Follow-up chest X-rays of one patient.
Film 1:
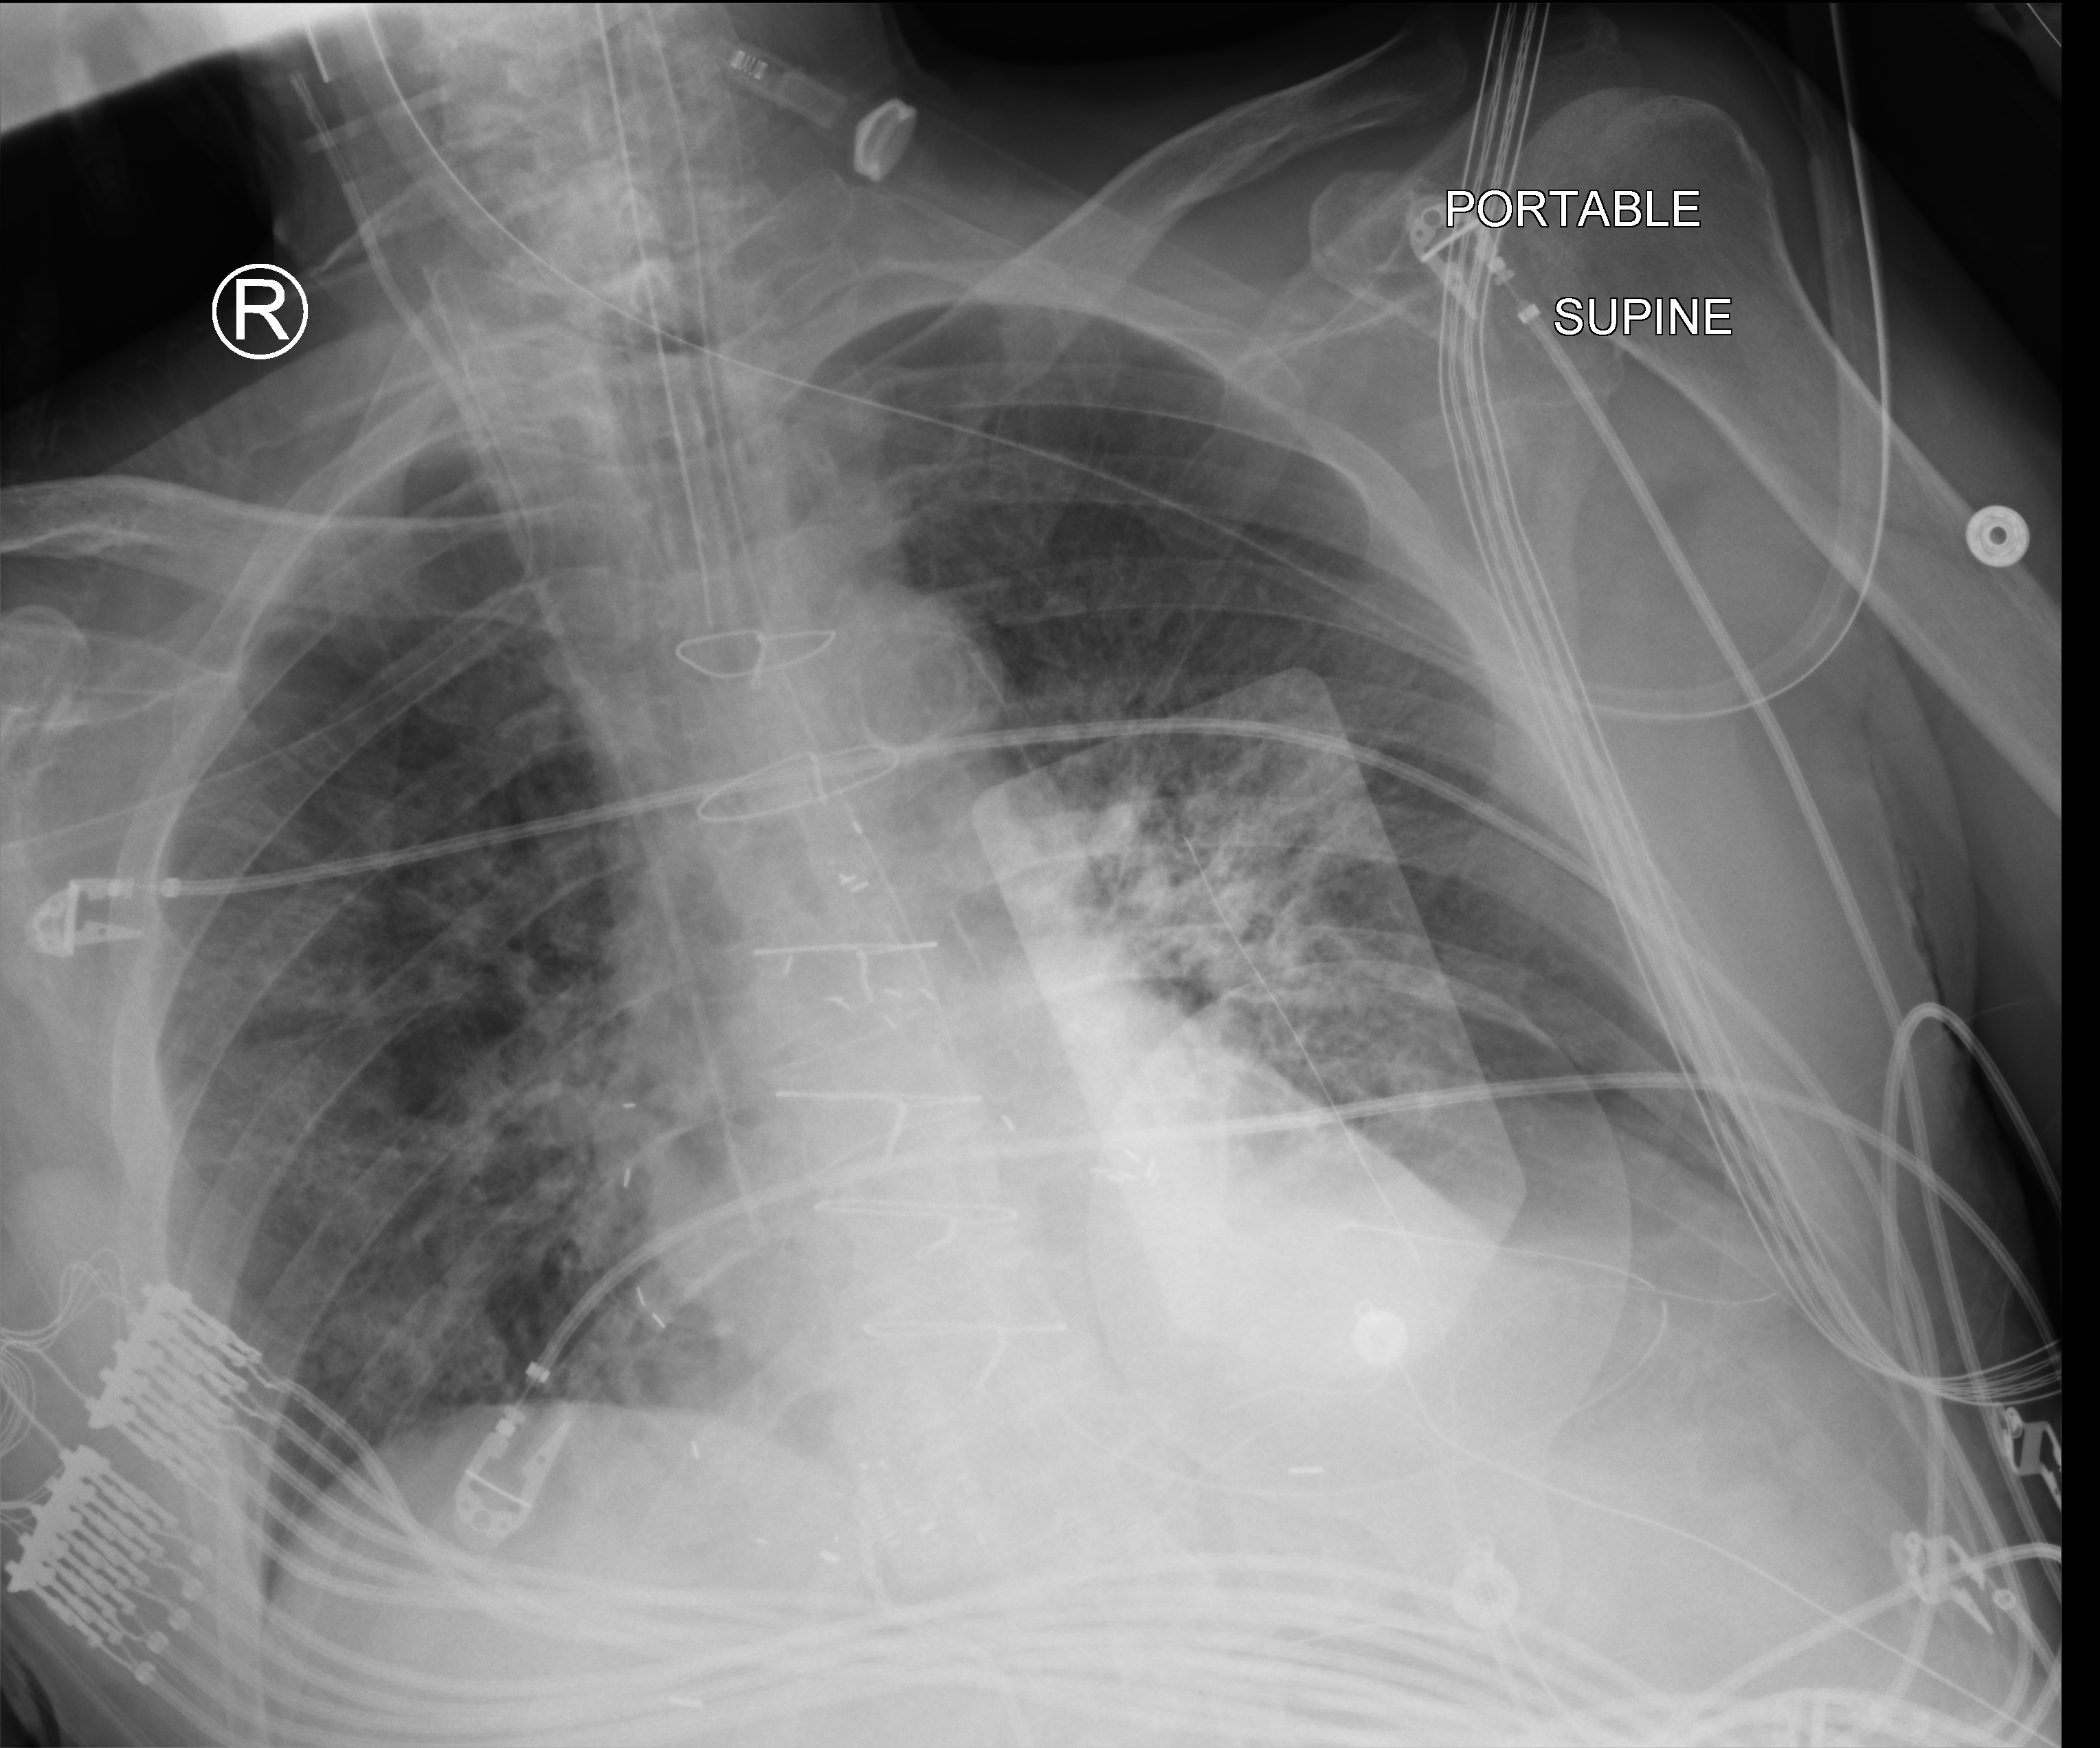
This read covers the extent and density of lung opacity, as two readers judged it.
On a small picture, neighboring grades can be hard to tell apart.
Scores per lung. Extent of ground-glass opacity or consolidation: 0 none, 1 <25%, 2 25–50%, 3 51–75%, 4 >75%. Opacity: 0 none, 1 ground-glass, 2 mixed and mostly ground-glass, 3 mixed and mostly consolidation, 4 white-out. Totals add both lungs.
{"reads": [{"right_extent": 2, "right_opacity": 1, "left_extent": 2, "left_opacity": 1}, {"right_extent": 3, "right_opacity": 2, "left_extent": 3, "left_opacity": 2}]}
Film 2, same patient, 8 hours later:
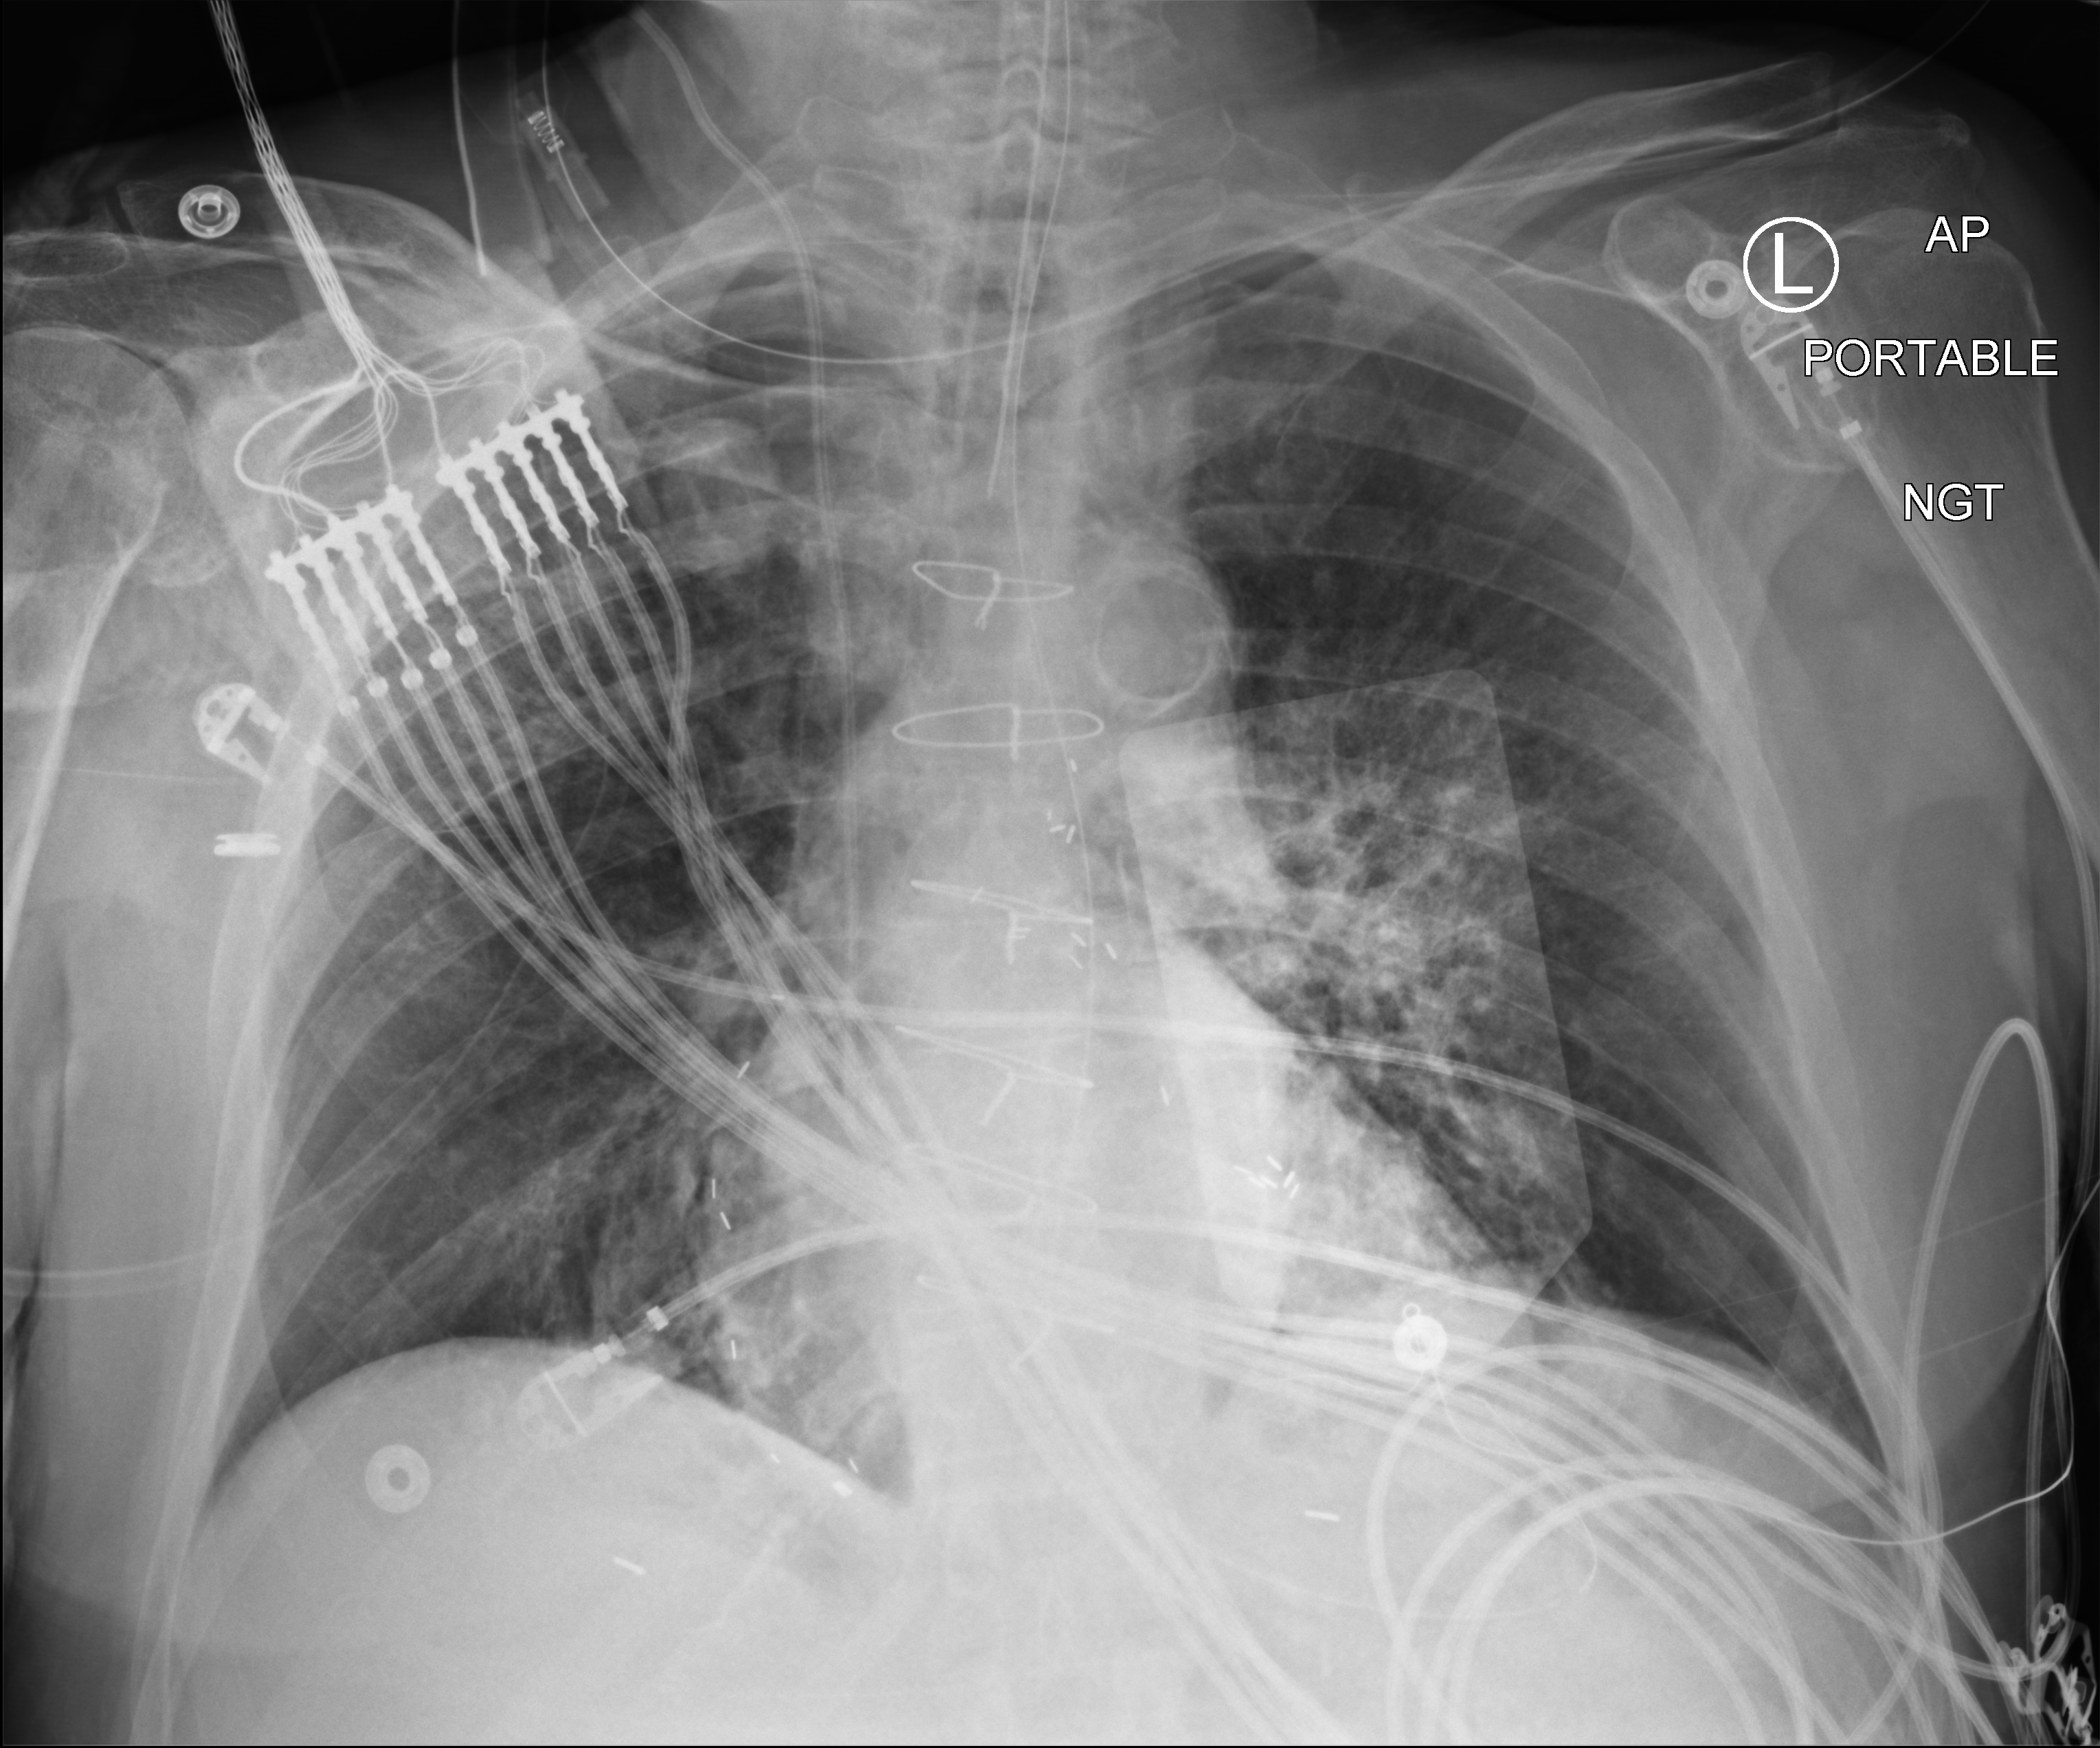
{"reads": [{"right_extent": 2, "right_opacity": 1, "left_extent": 2, "left_opacity": 2}, {"right_extent": 2, "right_opacity": 2, "left_extent": 2, "left_opacity": 3}]}
Mean total extent fell from 5 of 8 on the first film to 4 on the last.